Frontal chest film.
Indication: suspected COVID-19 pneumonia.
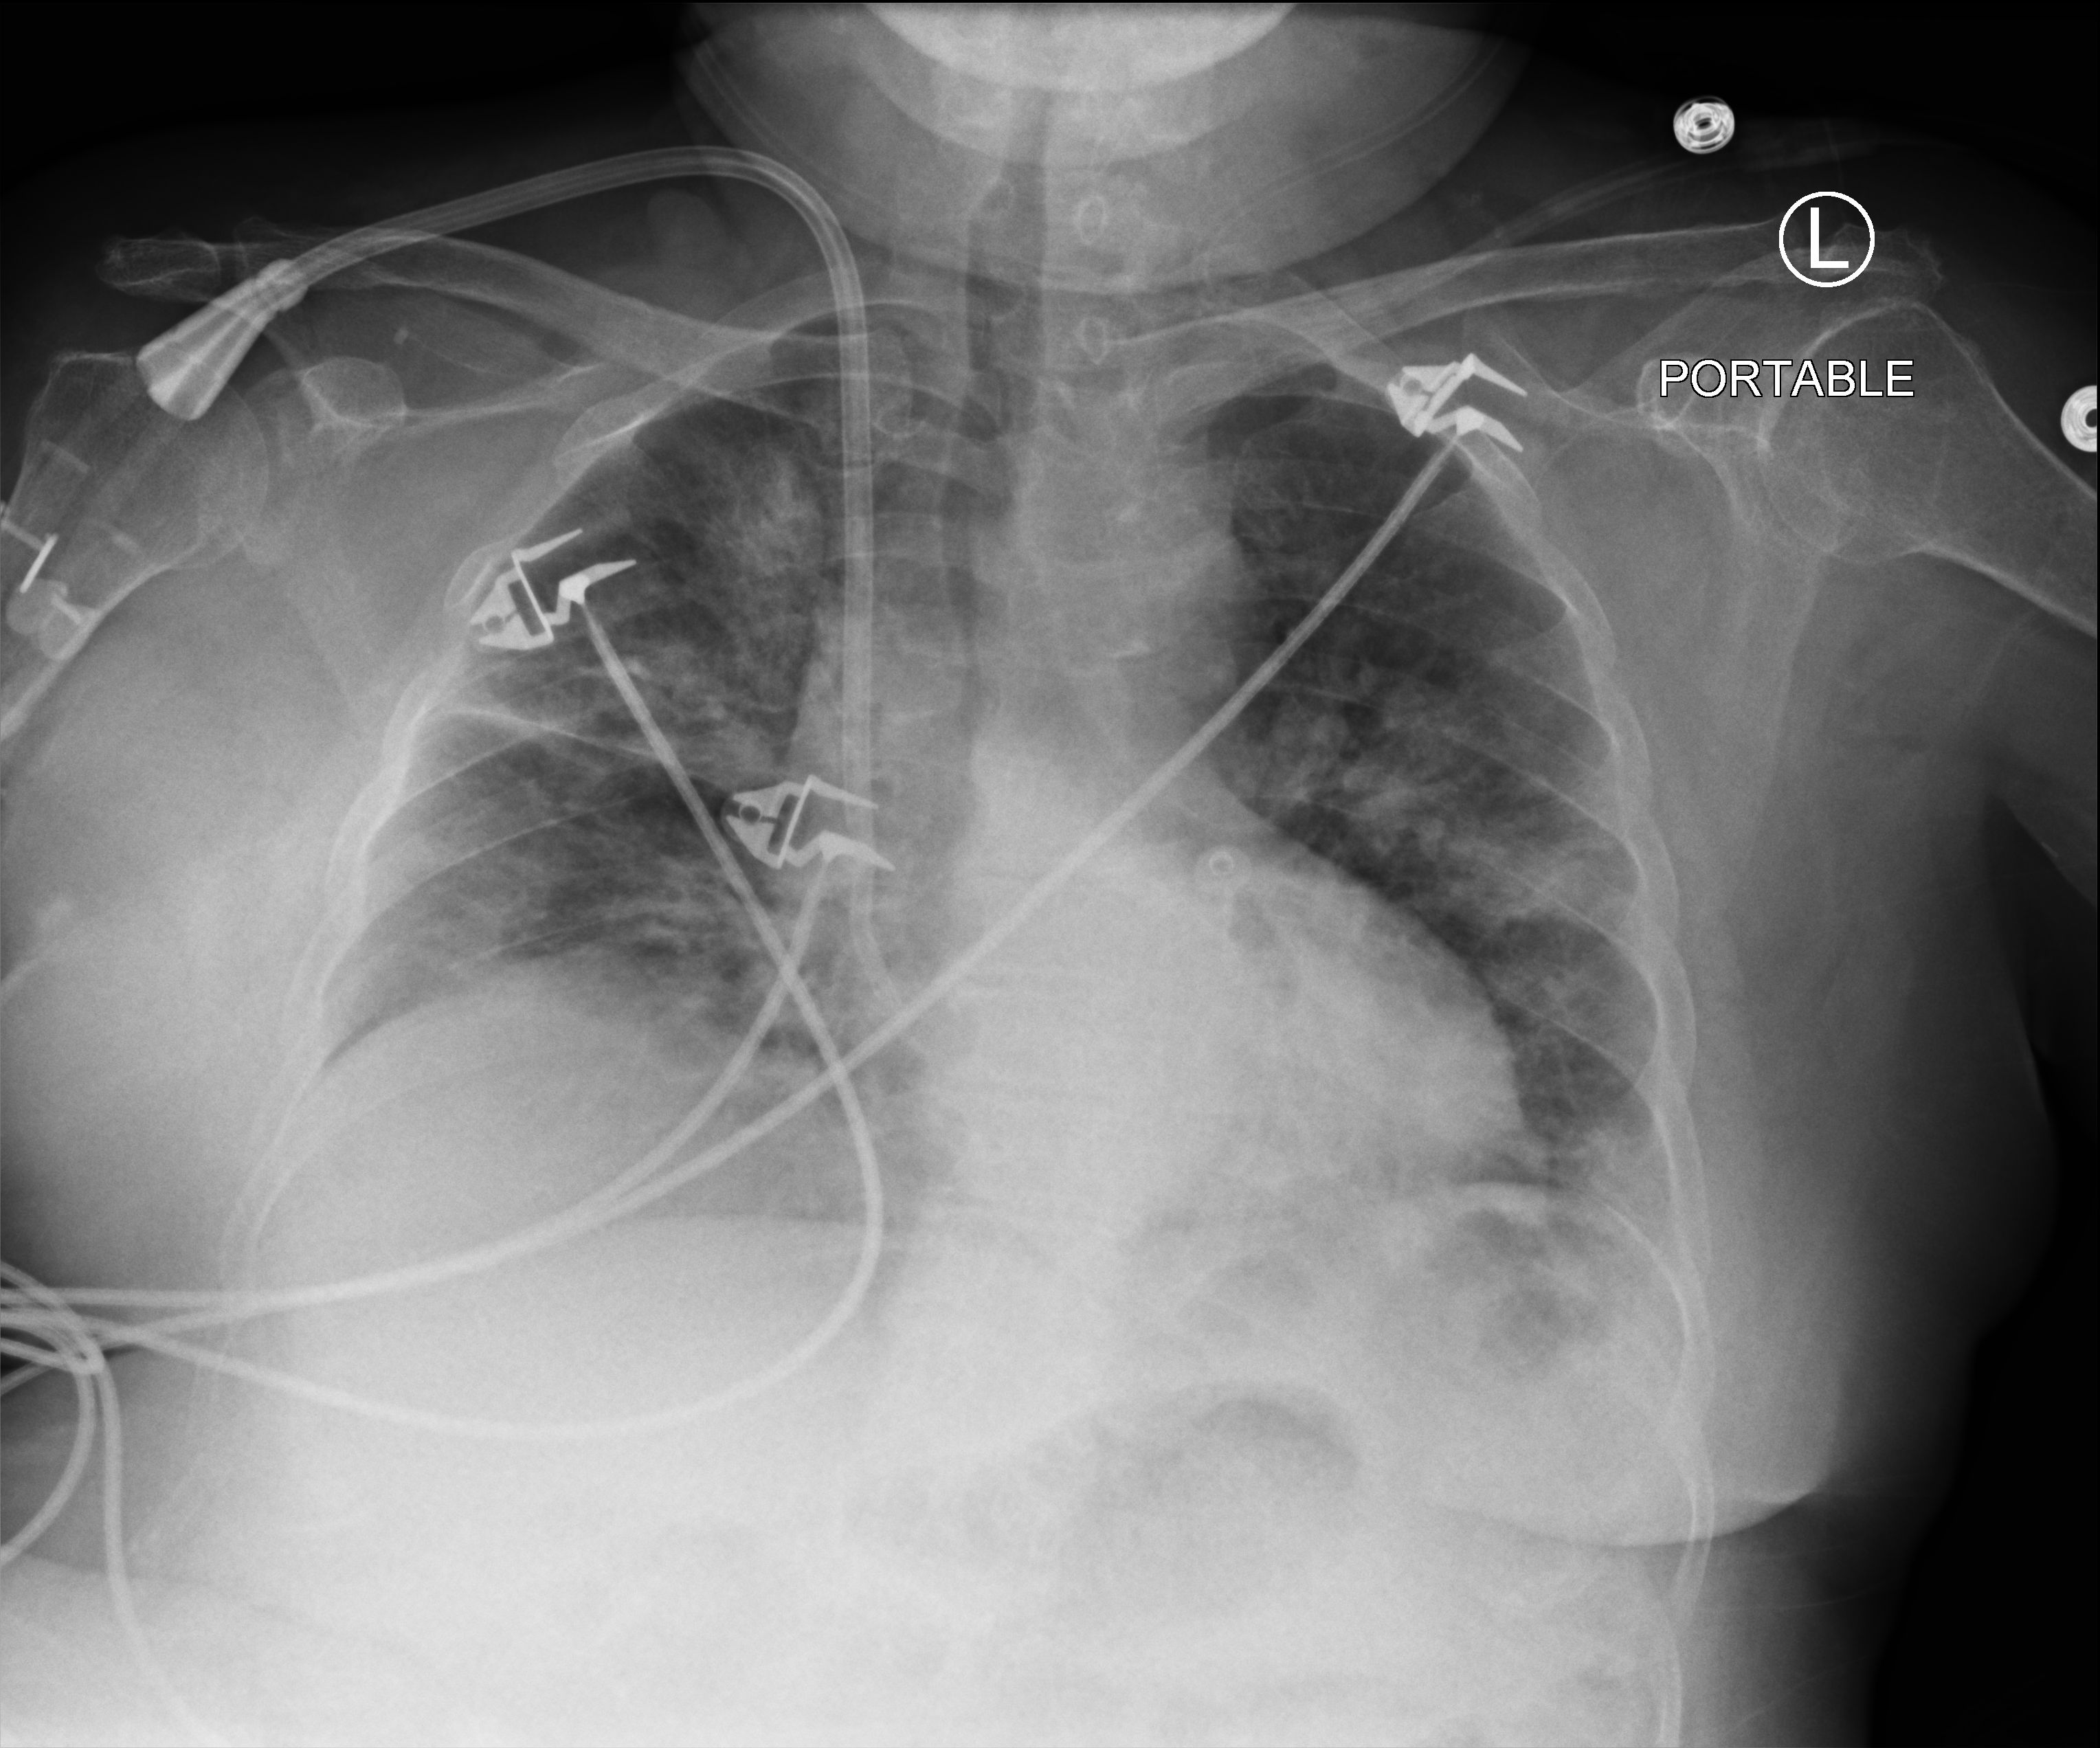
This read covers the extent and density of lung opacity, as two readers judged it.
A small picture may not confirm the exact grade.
Right lung: mixed opacity, mostly consolidation, involving 25–75% (readers differ). Left lung: mixed opacity, mostly consolidation, involving 25–50%.